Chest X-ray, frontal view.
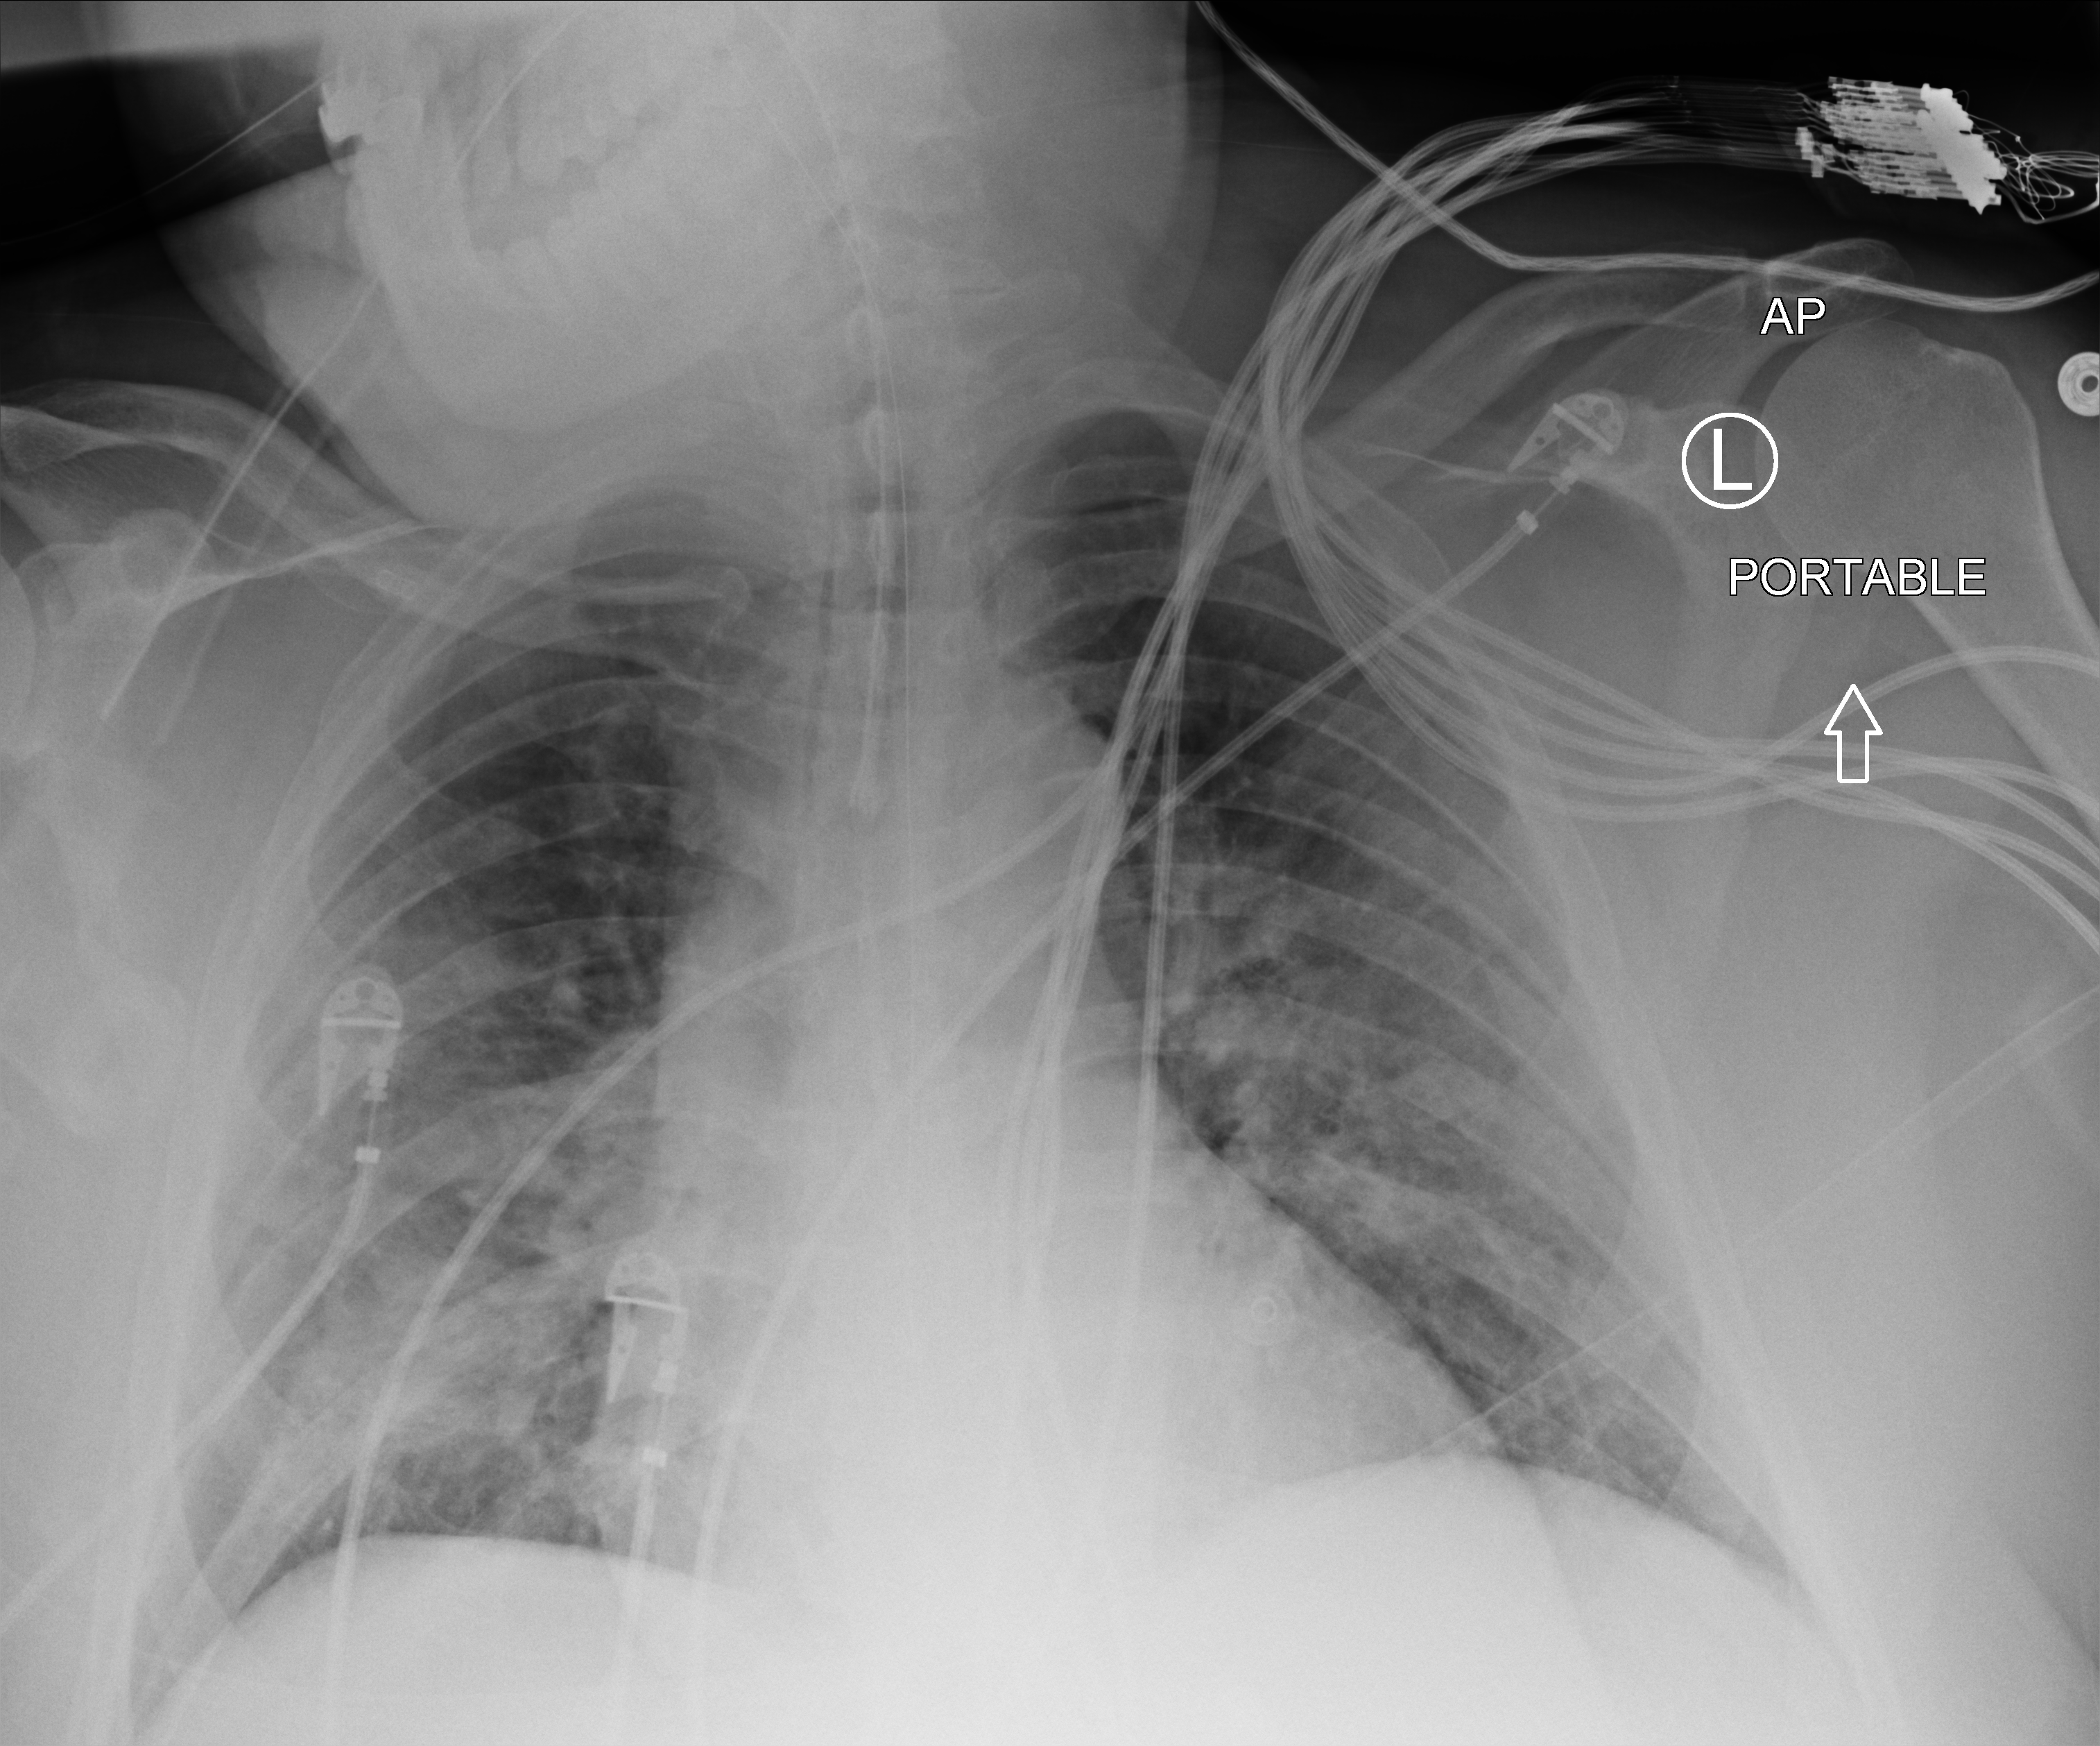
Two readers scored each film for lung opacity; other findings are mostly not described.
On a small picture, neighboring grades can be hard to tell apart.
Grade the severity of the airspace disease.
Right lung: mixed opacity, mostly consolidation, involving 51–75%. Left lung: mixed opacity, mostly ground-glass, involving 51–75%.